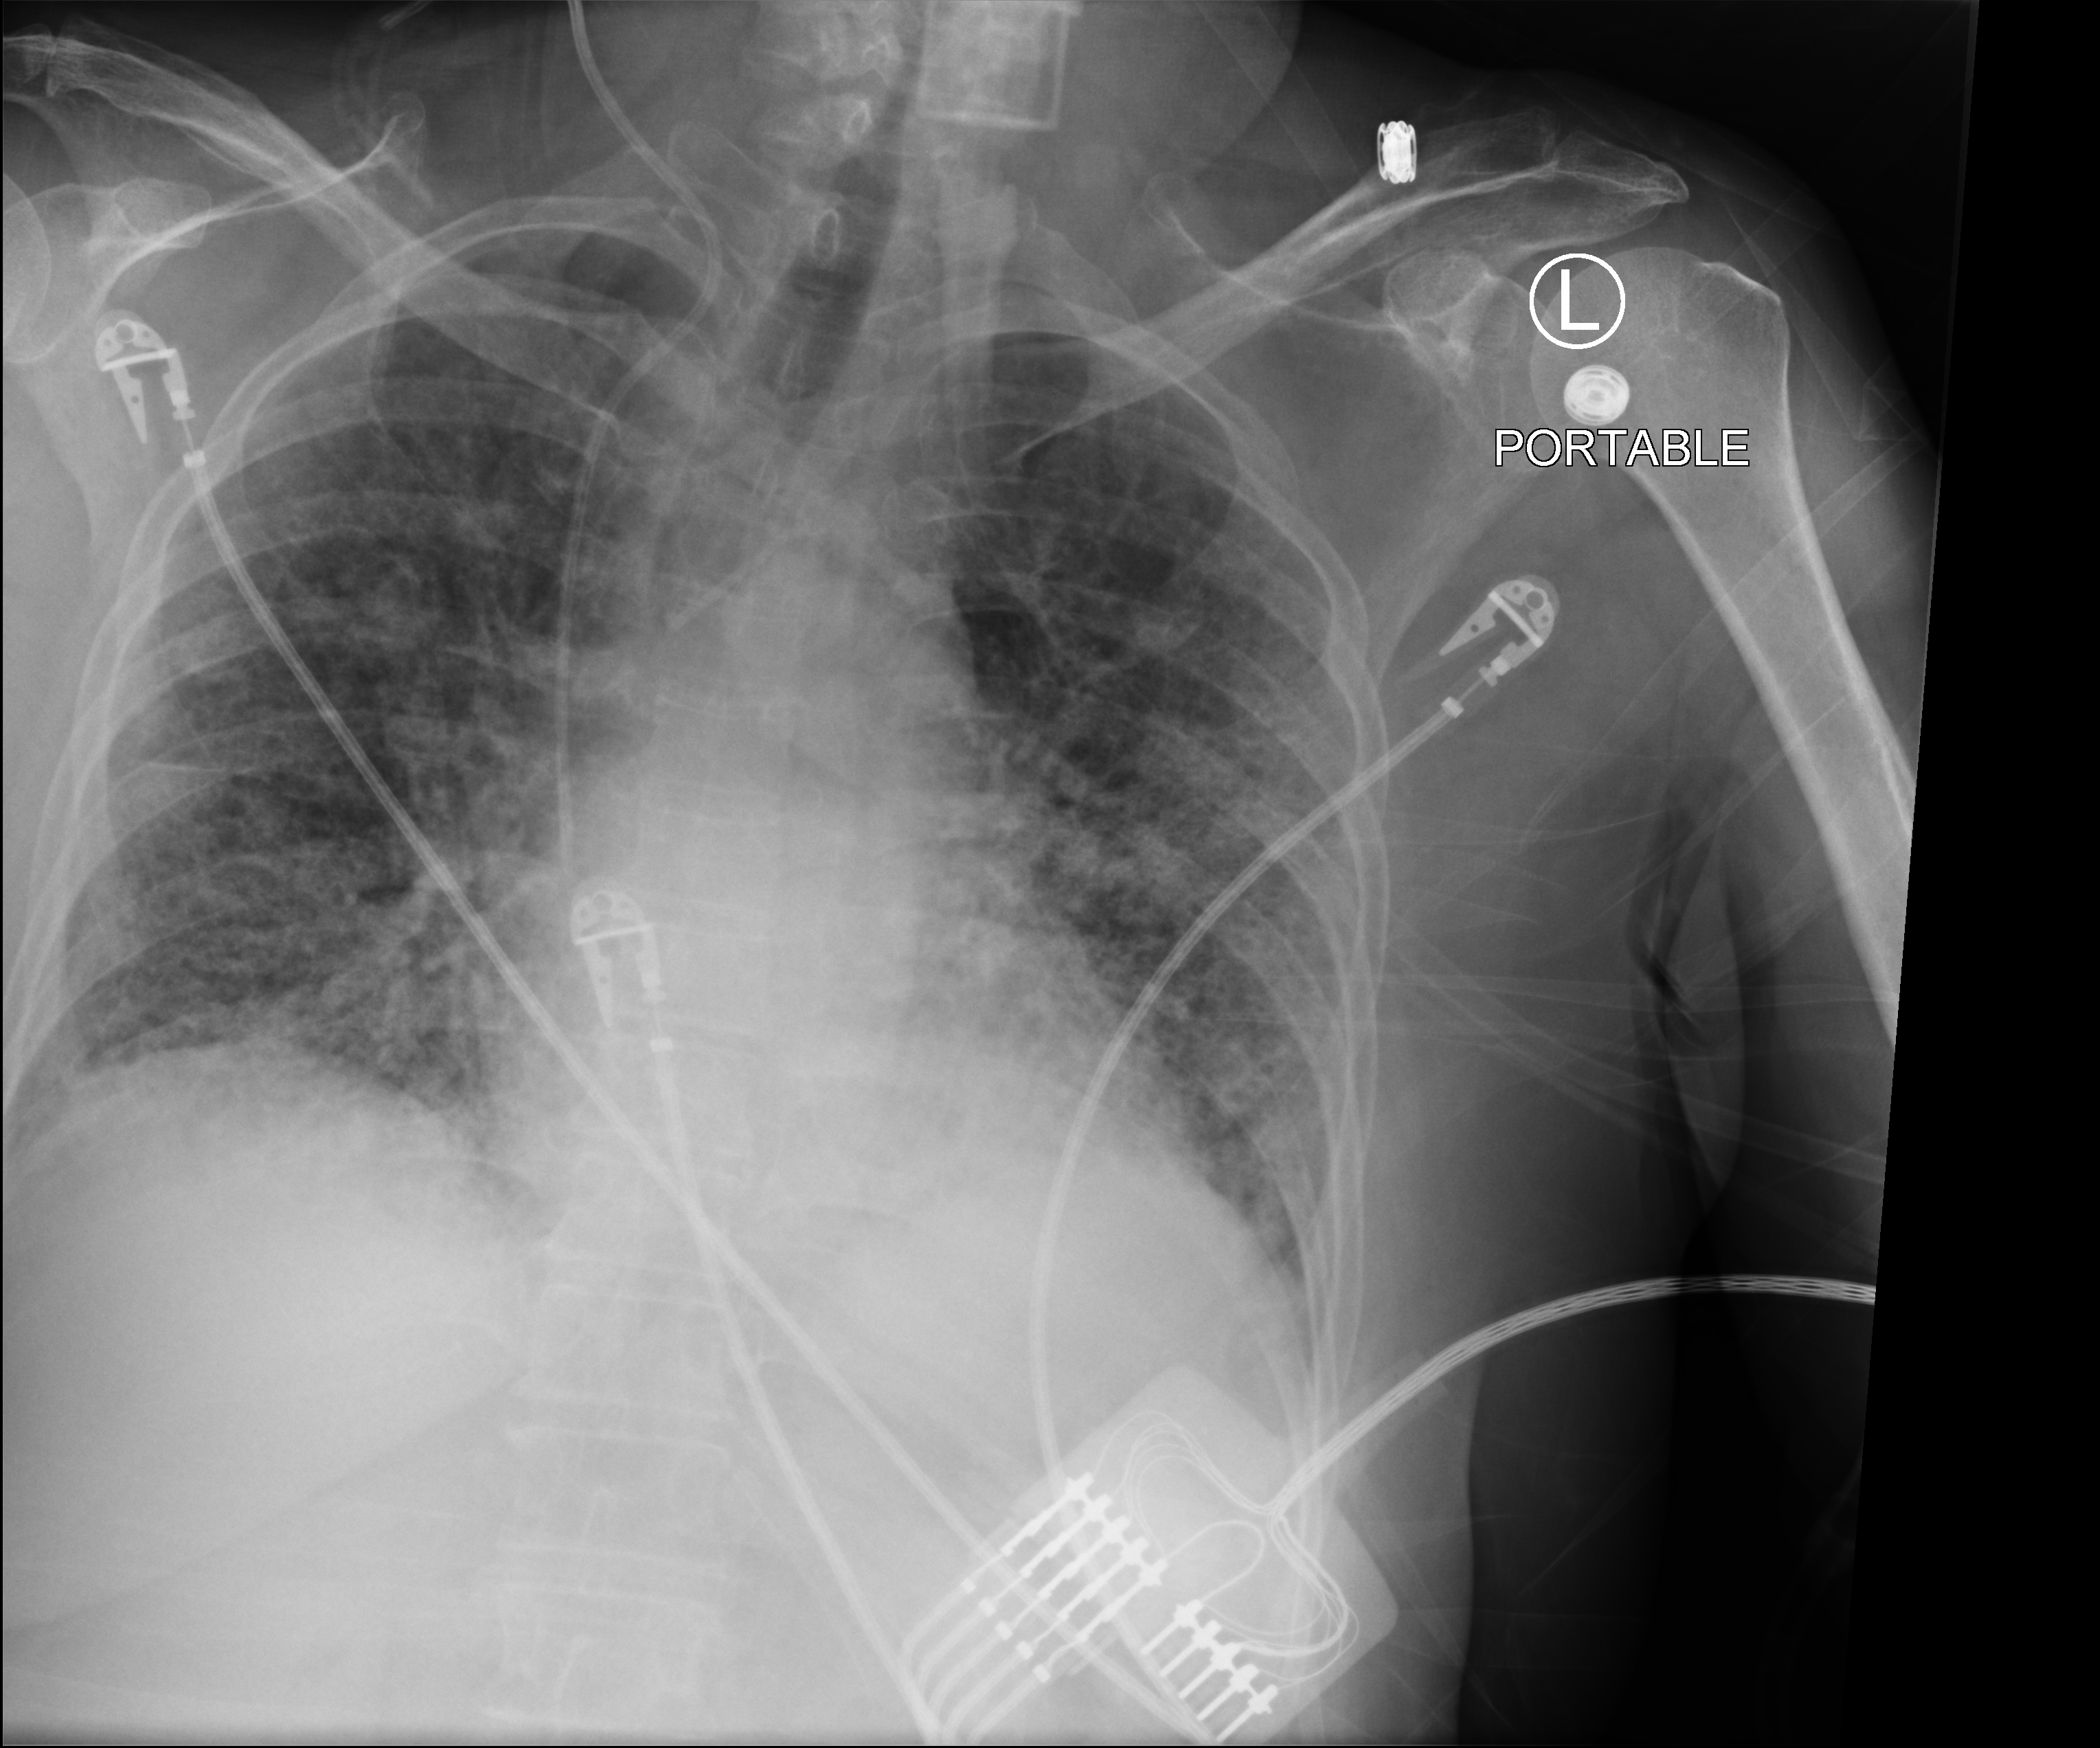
Chest X-ray, frontal view.
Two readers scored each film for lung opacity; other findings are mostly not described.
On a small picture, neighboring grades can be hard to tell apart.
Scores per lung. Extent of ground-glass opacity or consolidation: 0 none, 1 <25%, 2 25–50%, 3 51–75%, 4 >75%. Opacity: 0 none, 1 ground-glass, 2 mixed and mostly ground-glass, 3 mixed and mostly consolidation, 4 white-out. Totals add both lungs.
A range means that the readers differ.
Right lung extent 3–4, opacity 2–3; left lung extent 3, opacity 2–3. Mean totals: extent 6.5 of 8, opacity 5 of 8.